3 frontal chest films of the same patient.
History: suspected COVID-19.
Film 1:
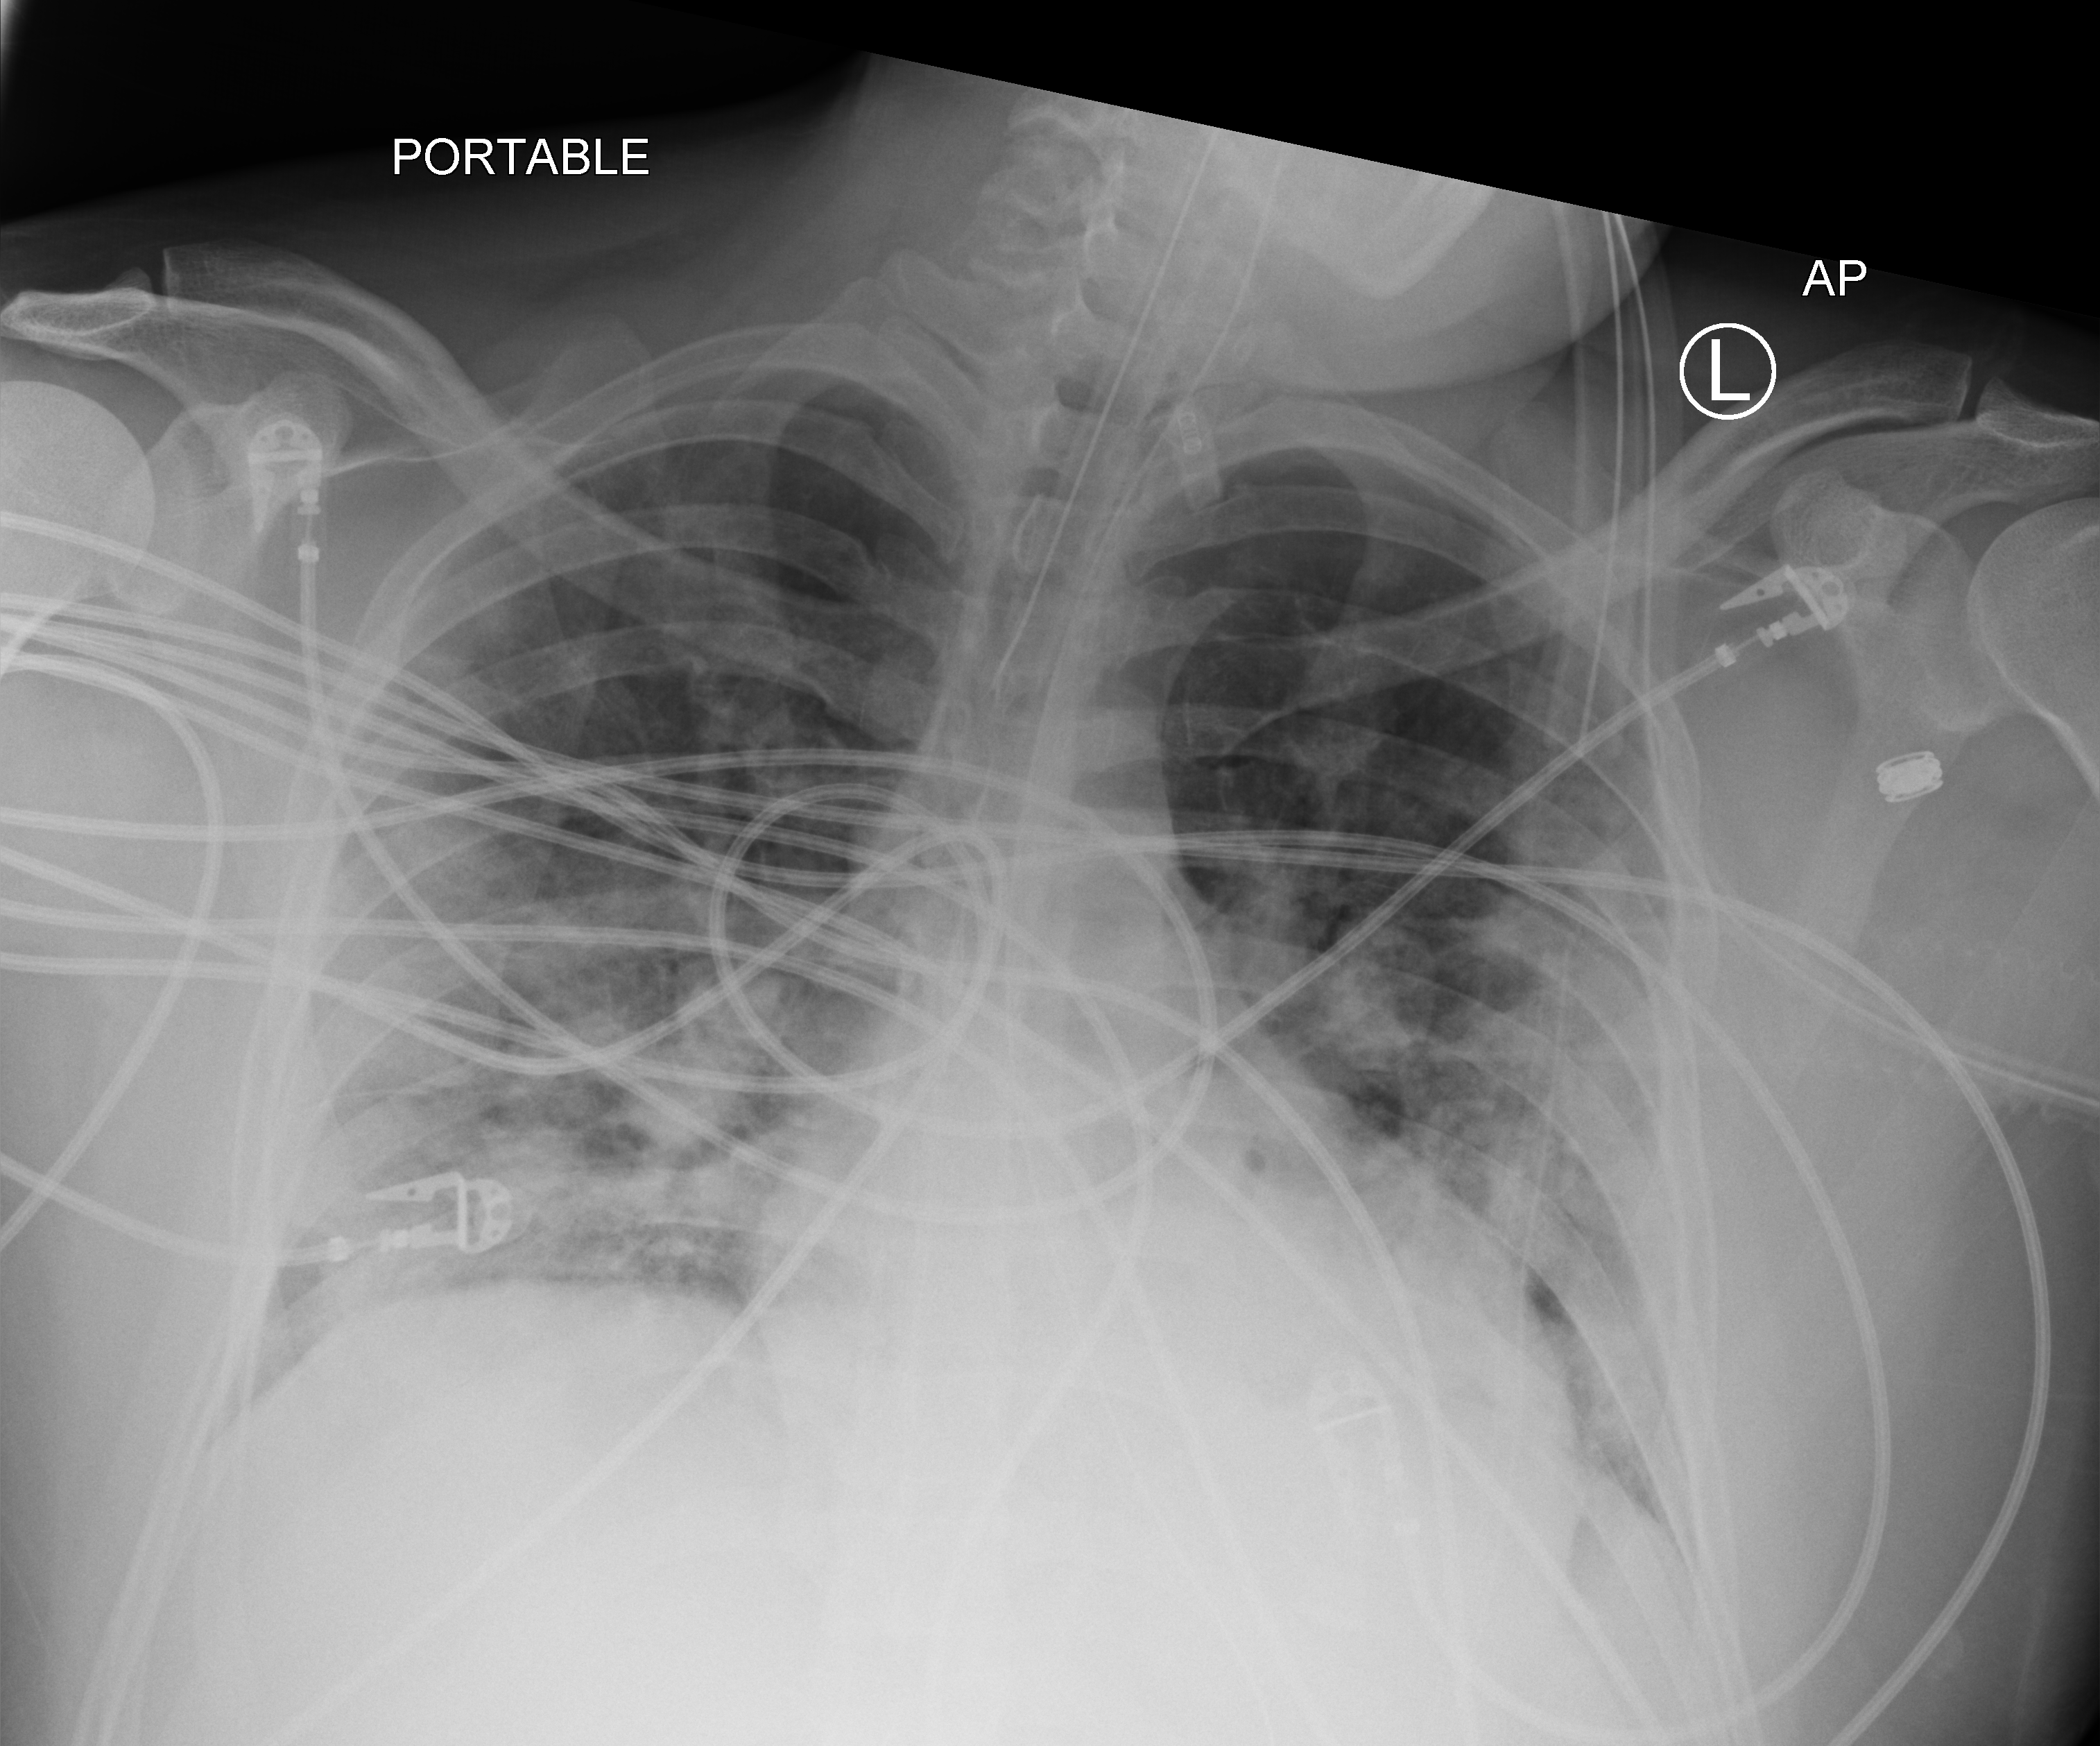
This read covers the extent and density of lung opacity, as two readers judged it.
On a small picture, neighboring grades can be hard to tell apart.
Right lung: mixed opacity, mostly ground-glass, involving 51–75%. Left lung: mixed opacity, mostly ground-glass, involving 51–75%.
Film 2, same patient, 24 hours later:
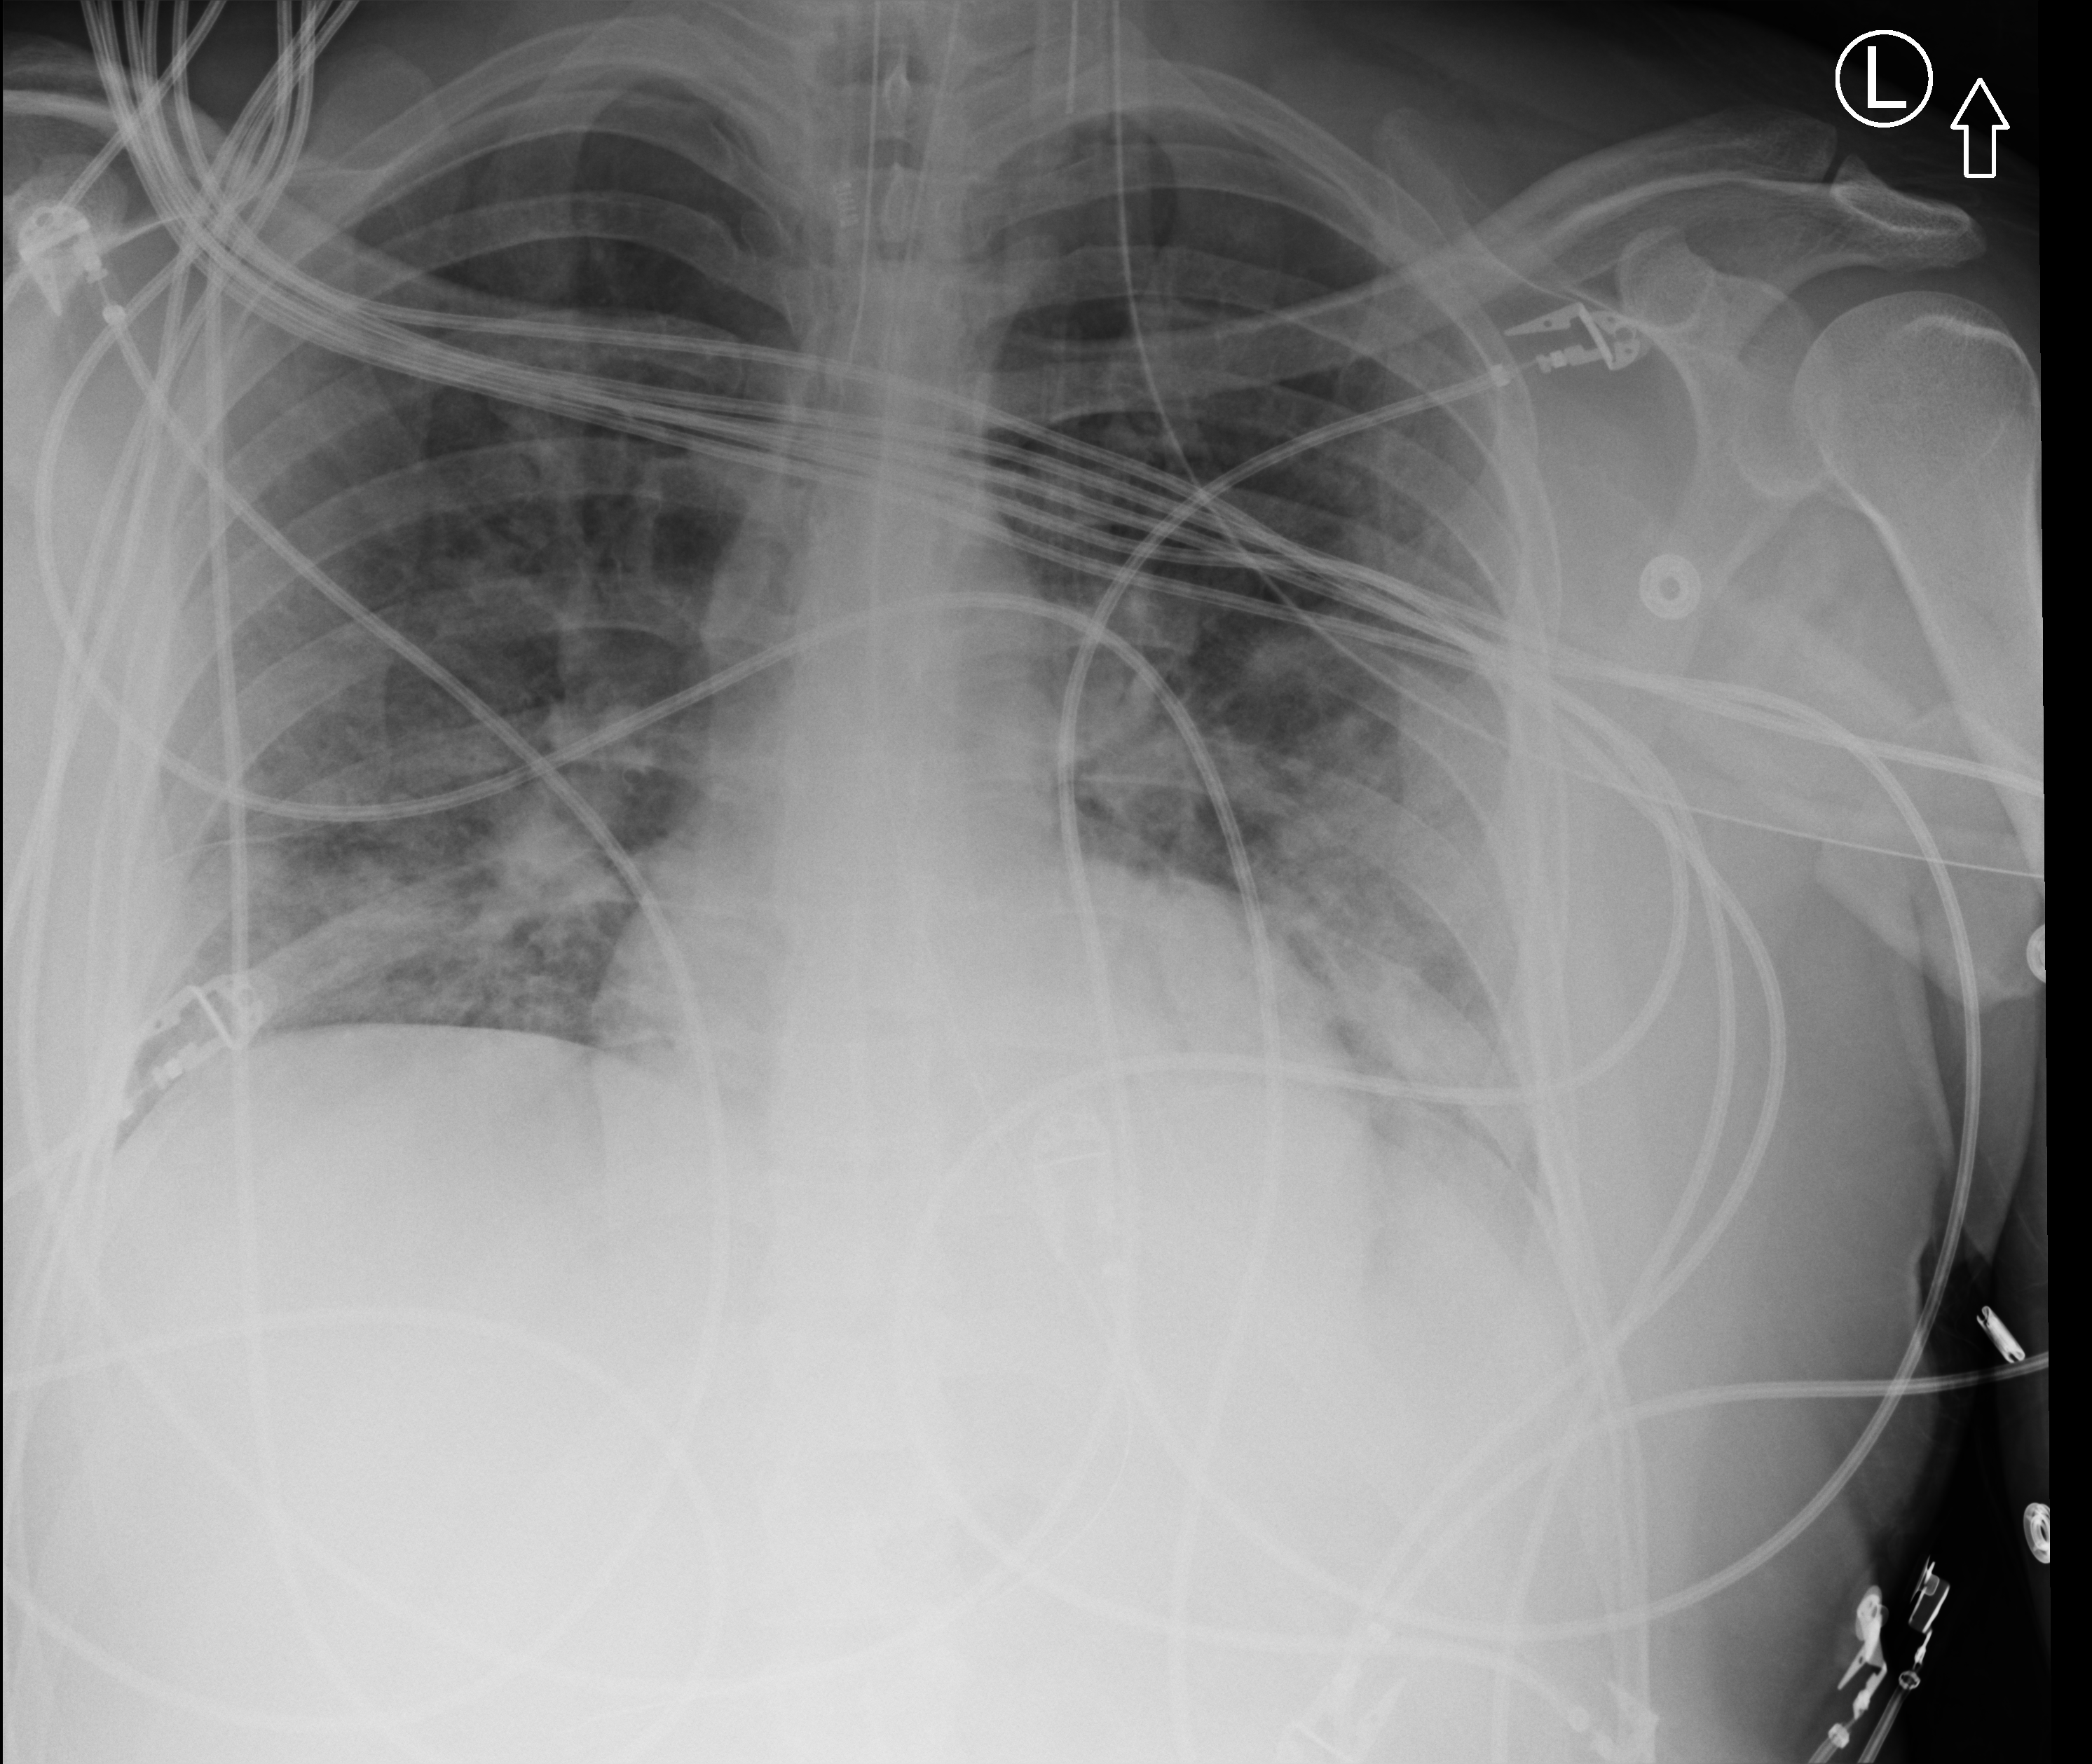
Right lung: mixed opacity, mostly ground-glass, involving 25–75% (readers differ). Left lung: mixed opacity, mostly ground-glass, involving 25–75% (readers differ).
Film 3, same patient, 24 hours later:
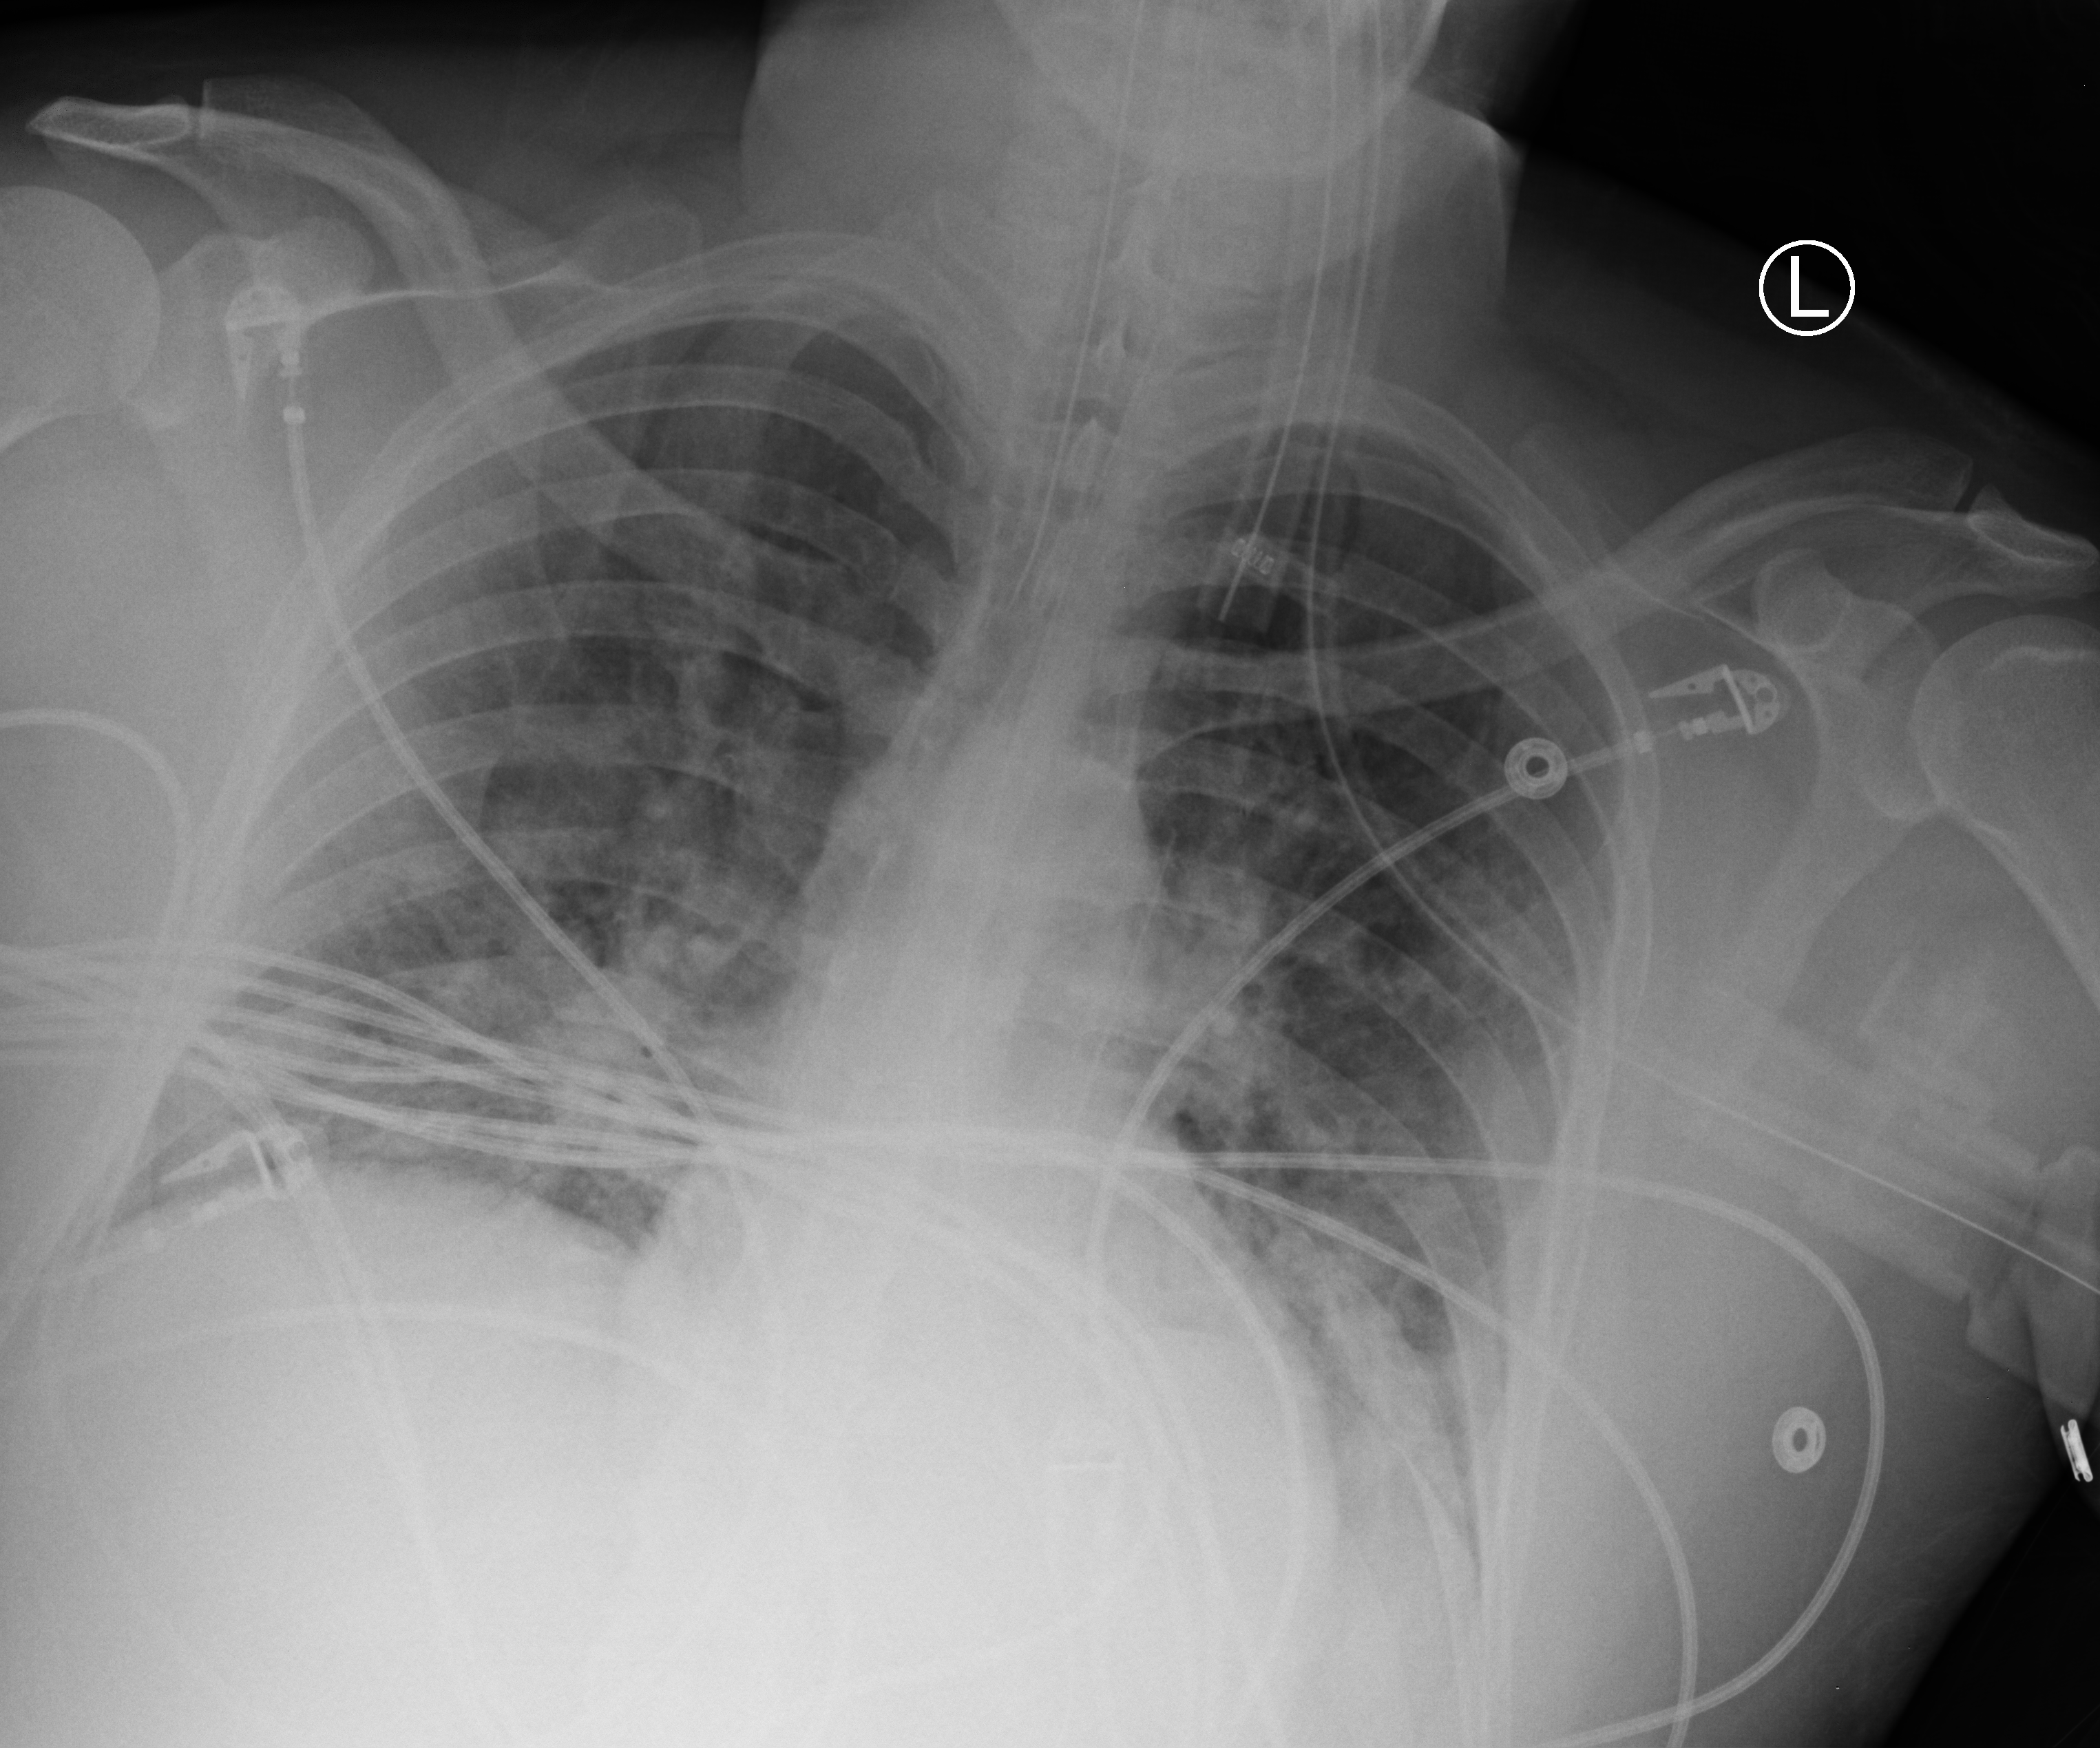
Right lung: mixed opacity, mostly ground-glass, involving 25–75% (readers differ). Left lung: mixed opacity, mostly ground-glass, involving 25–50%.
Mean total extent fell from 6 of 8 on the first film to 4.5 on the last.